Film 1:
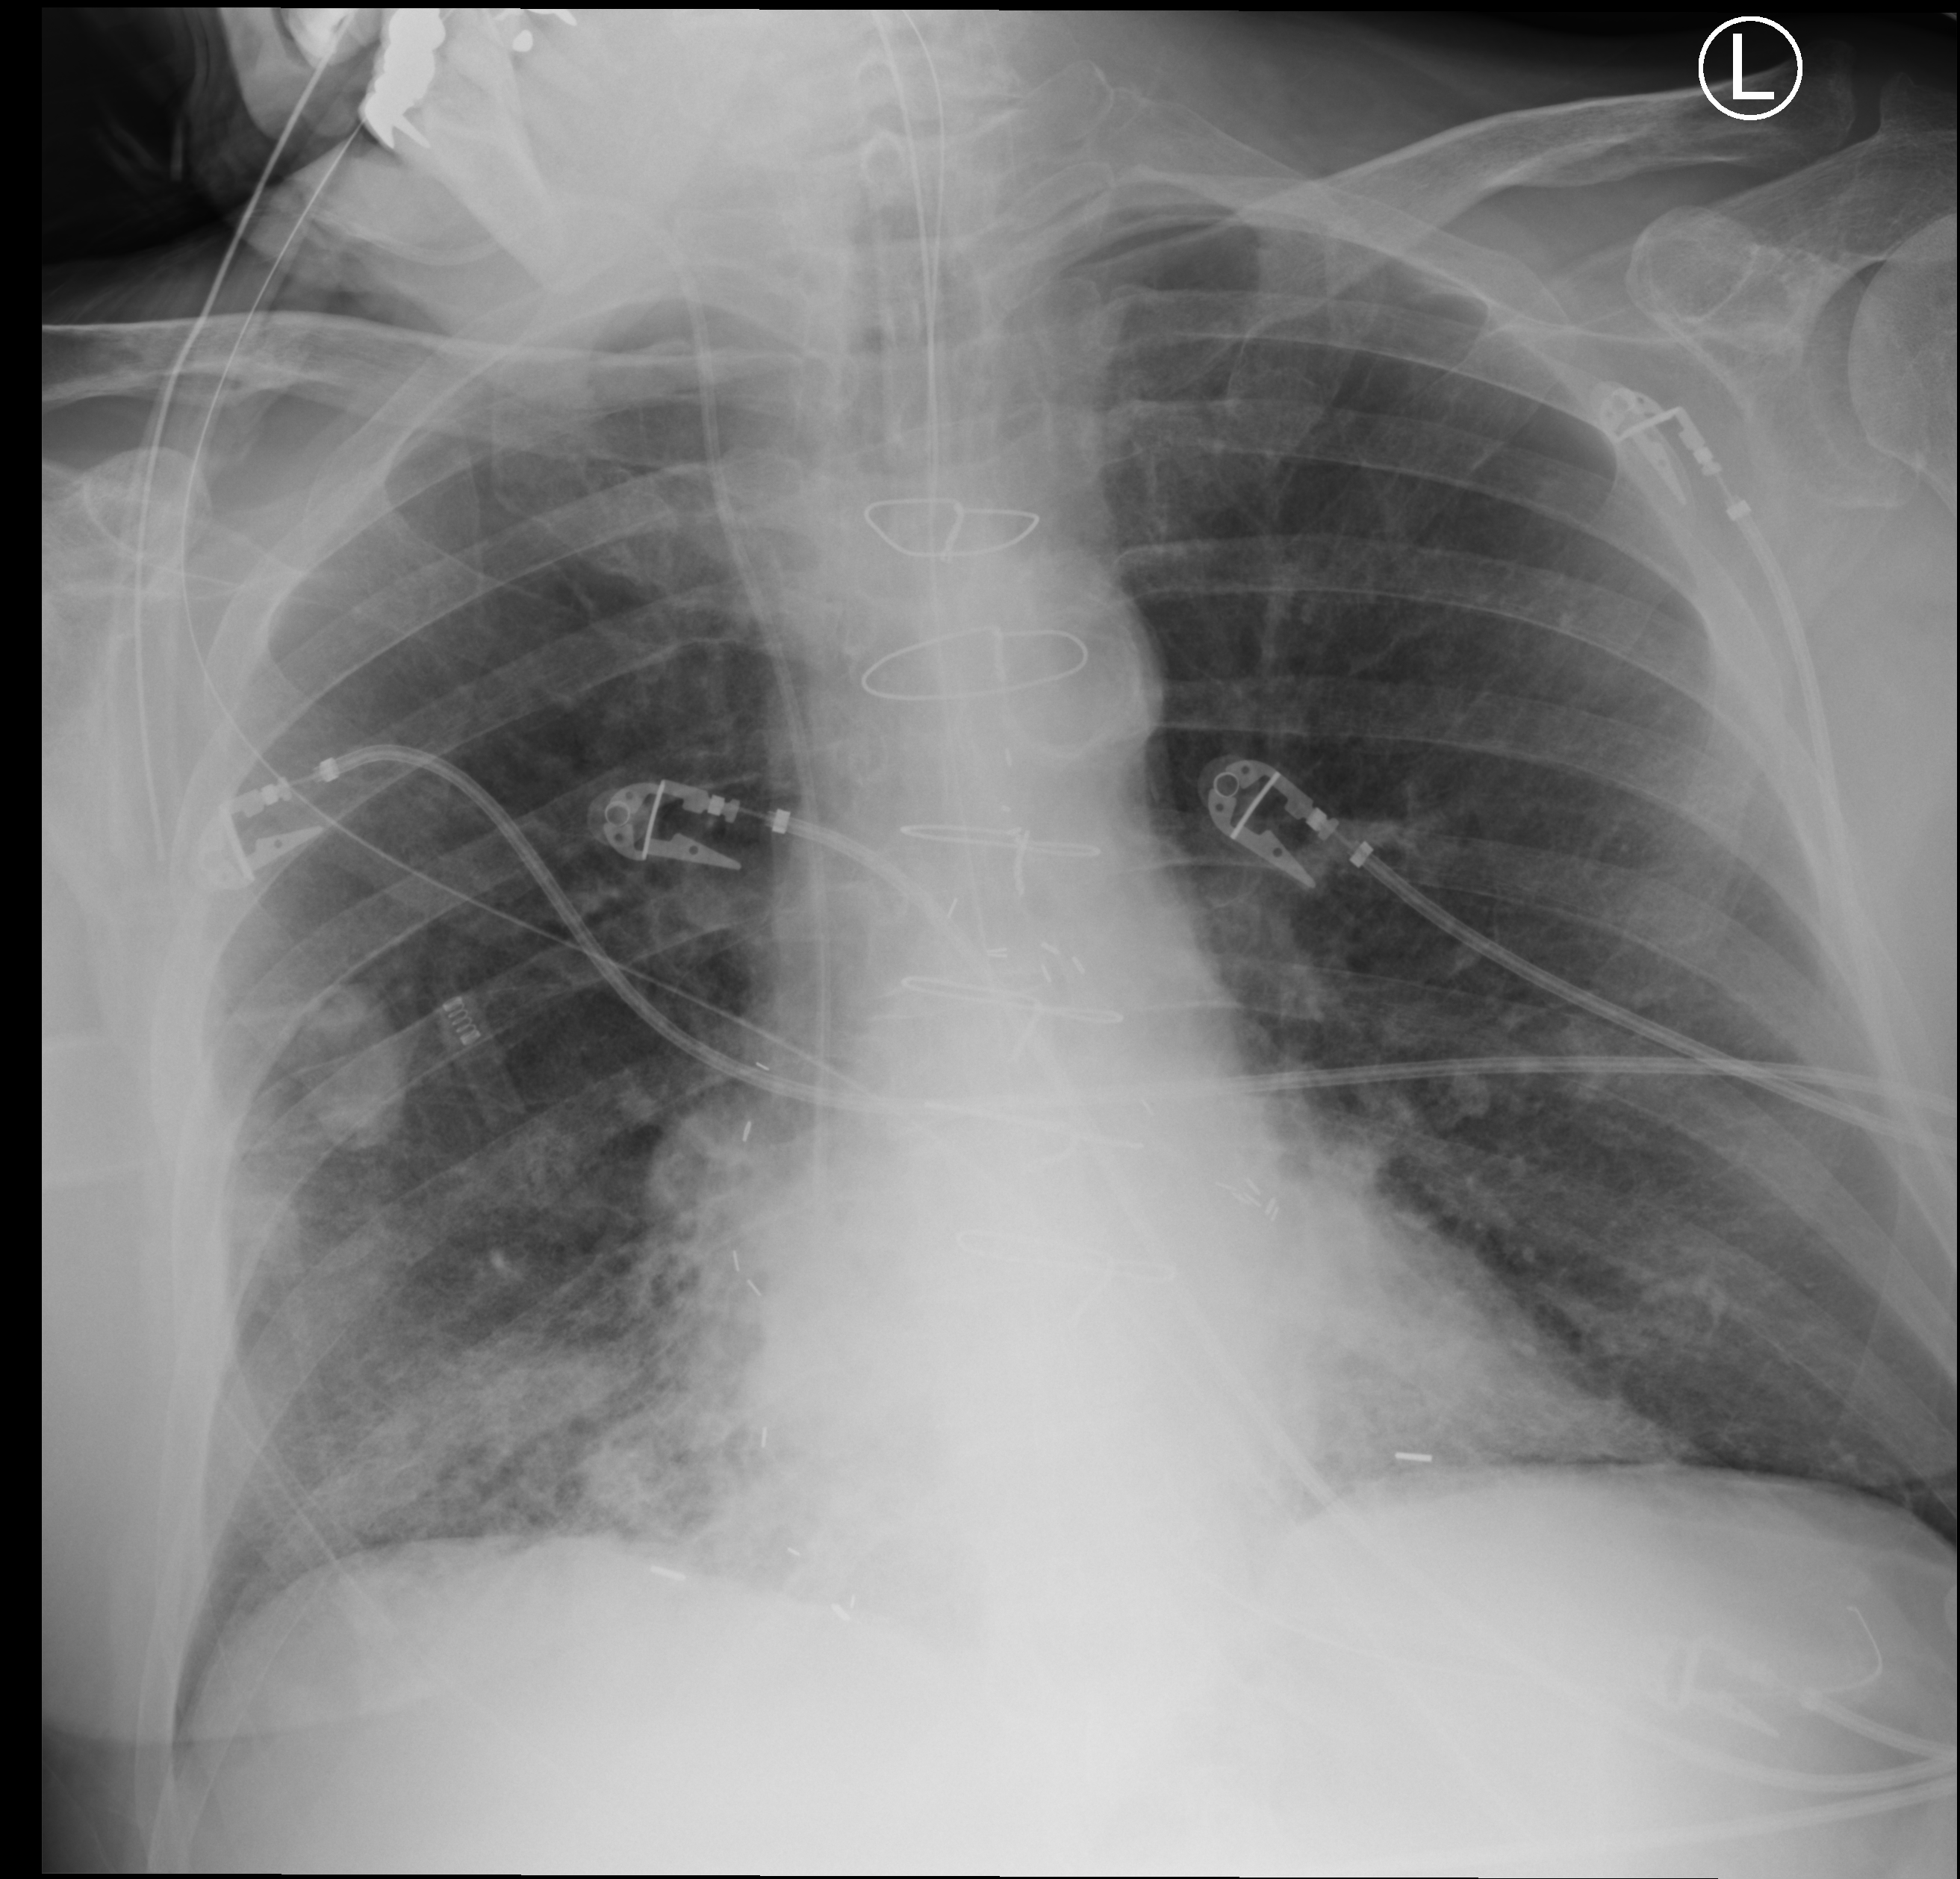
Chest X-ray, frontal view.
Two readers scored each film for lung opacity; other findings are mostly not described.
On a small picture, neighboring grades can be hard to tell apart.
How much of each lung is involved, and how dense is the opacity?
Right lung: one reader saw mixed opacity, mostly consolidation, involving 25–50%; the other saw mixed opacity, mostly ground-glass, involving 25–50%. Left lung: one reader saw mixed opacity, mostly ground-glass, involving 25–50%; the other saw ground-glass opacity, involving under 25%.
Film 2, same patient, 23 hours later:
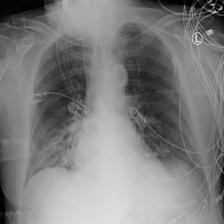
Right lung: mixed opacity, mostly ground-glass, involving 25–50%. Left lung: ground-glass opacity, involving under 25%.
From the first film to the last, mean total extent fell from 3.5 to 3 of 8.